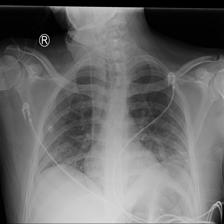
Chest X-ray, frontal view.
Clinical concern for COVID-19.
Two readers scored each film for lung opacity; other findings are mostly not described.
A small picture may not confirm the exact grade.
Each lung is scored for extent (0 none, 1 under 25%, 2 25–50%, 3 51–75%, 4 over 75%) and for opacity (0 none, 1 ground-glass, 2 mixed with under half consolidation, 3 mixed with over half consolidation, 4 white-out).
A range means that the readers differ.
Right lung extent 1, opacity 1; left lung extent 1, opacity 1–2. Mean totals: extent 2 of 8, opacity 2.5 of 8.